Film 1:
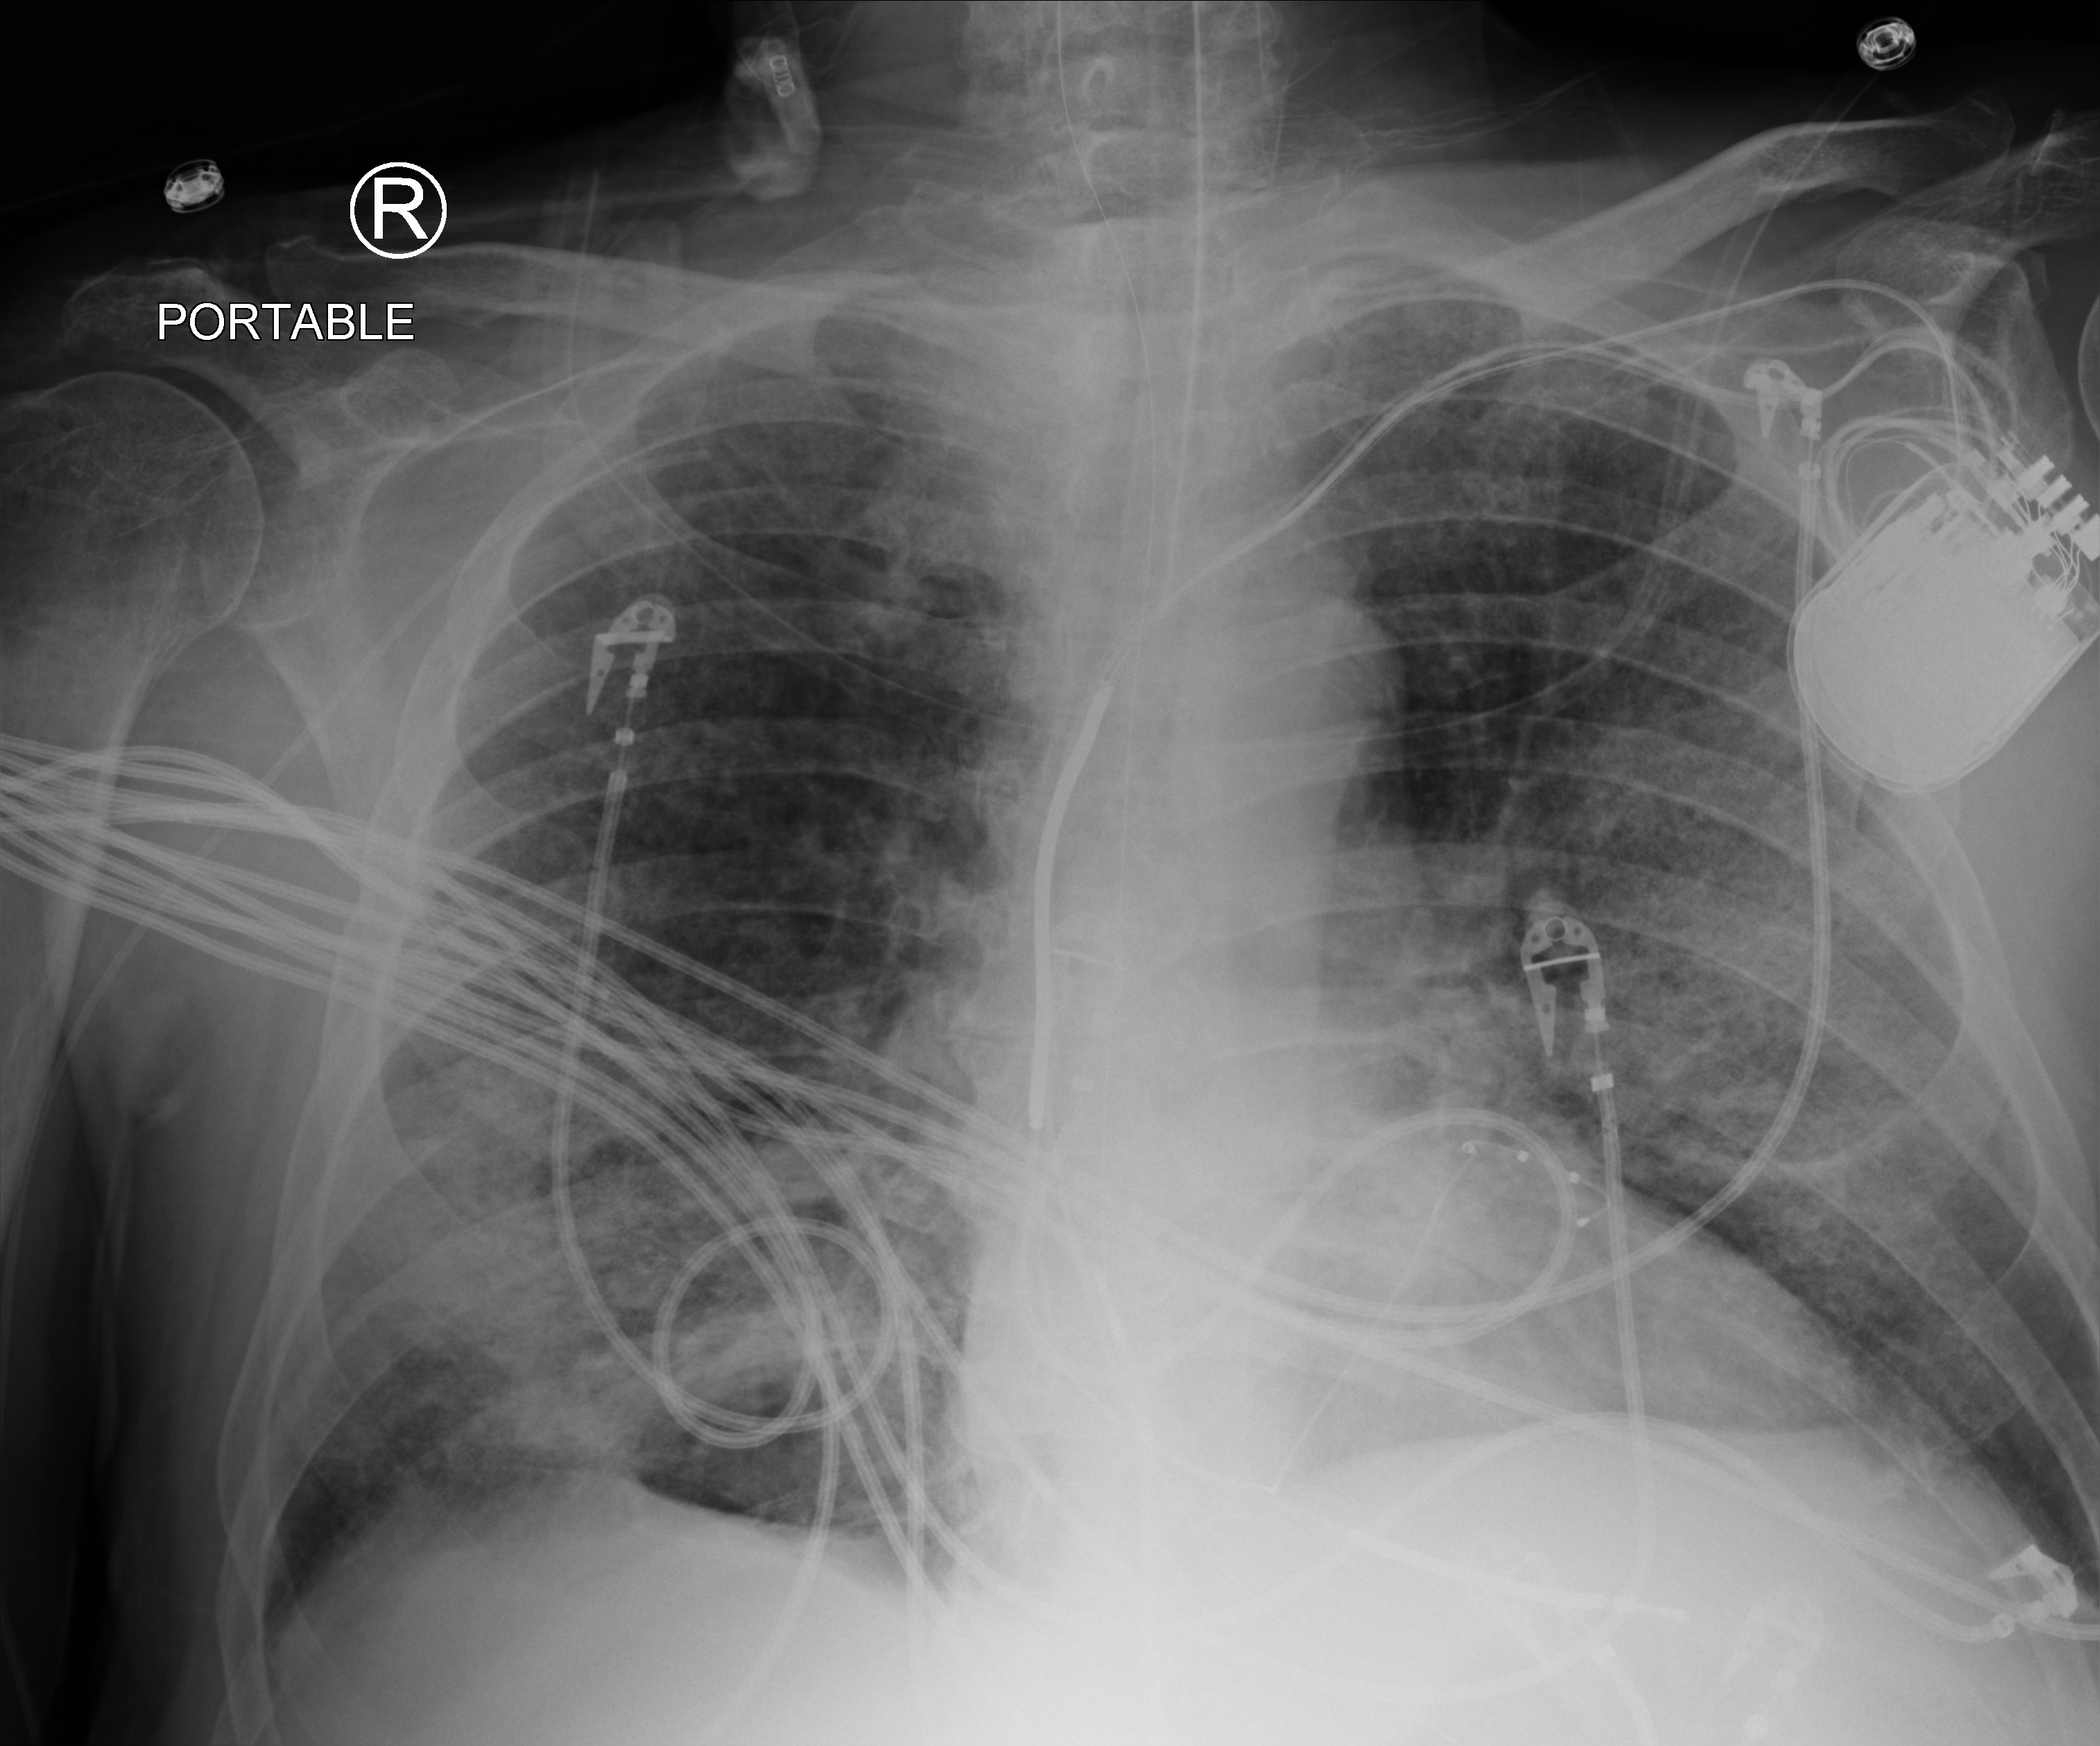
Chest X-ray, frontal view.
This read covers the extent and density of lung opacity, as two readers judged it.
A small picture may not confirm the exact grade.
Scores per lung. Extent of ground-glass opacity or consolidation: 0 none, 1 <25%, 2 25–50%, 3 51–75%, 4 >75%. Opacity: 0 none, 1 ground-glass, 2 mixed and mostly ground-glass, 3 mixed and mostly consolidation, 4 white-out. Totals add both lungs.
Reader 1: extent right 3, left 4 (total 7); opacity right 3, left 3 (total 6).
Reader 2: extent right 2, left 3 (total 5); opacity right 3, left 3 (total 6).
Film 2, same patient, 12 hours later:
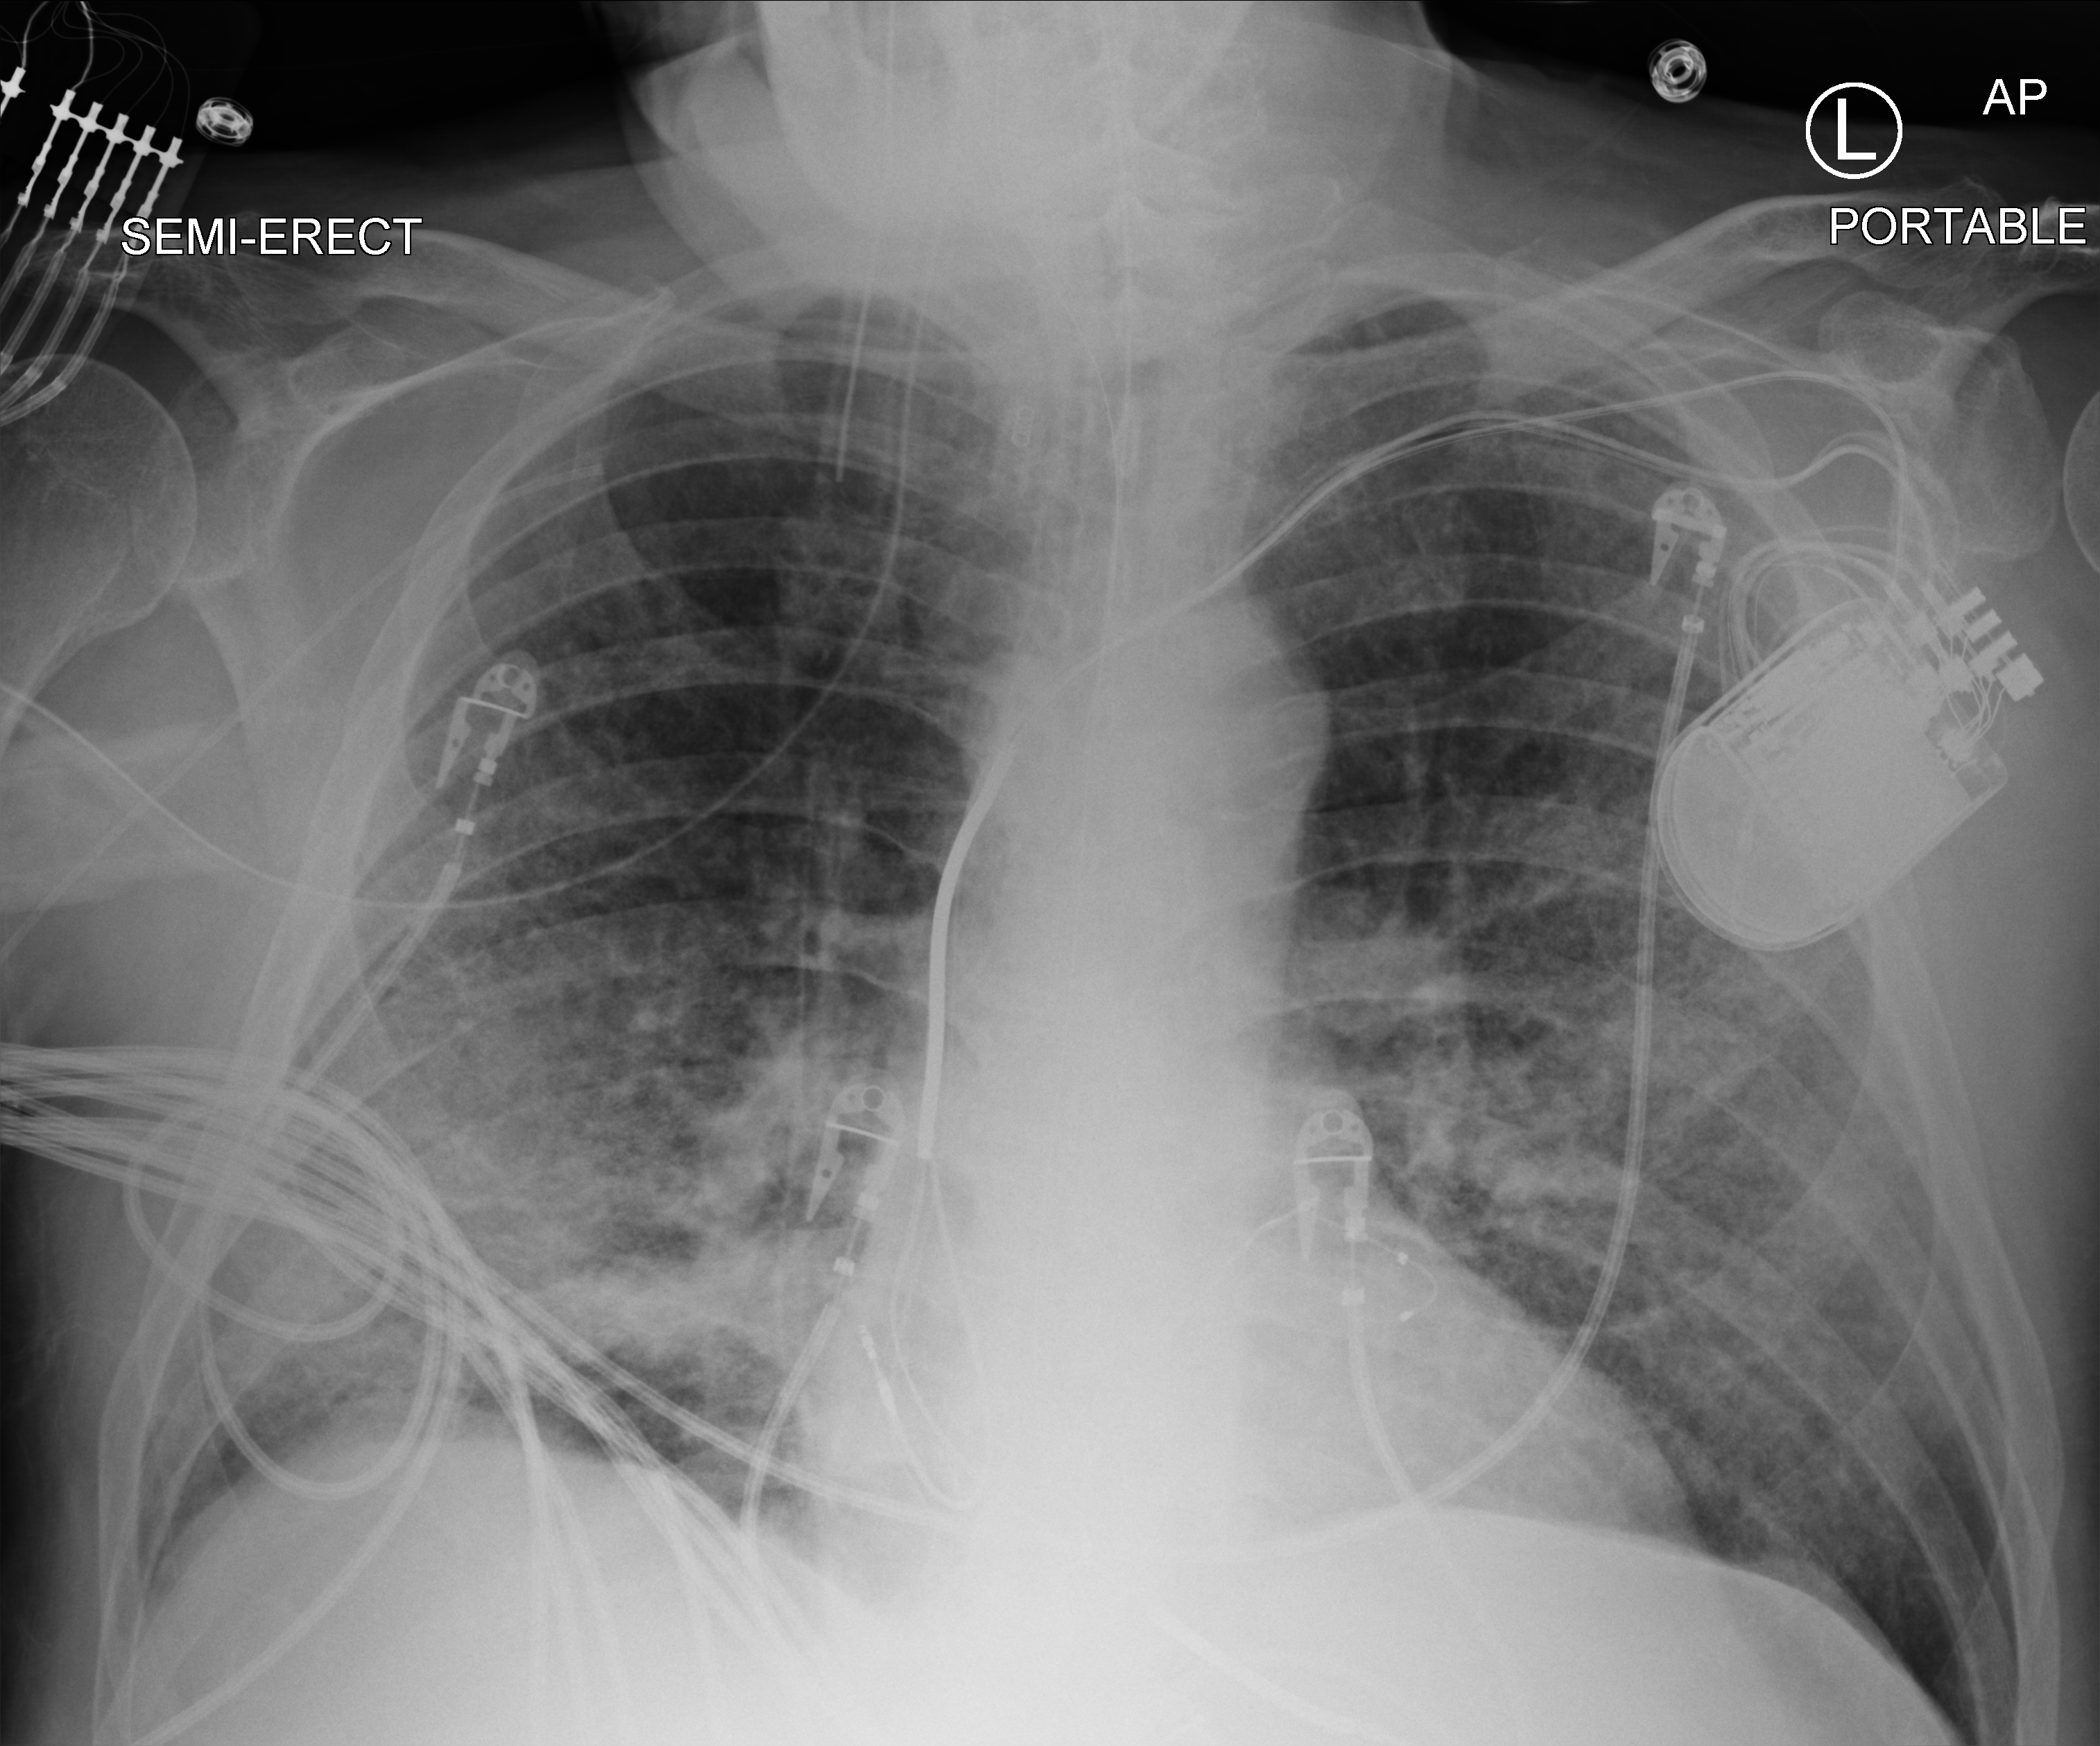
Reader 1: extent right 3, left 3 (total 6); opacity right 3, left 3 (total 6).
Reader 2: extent right 2, left 3 (total 5); opacity right 3, left 3 (total 6).
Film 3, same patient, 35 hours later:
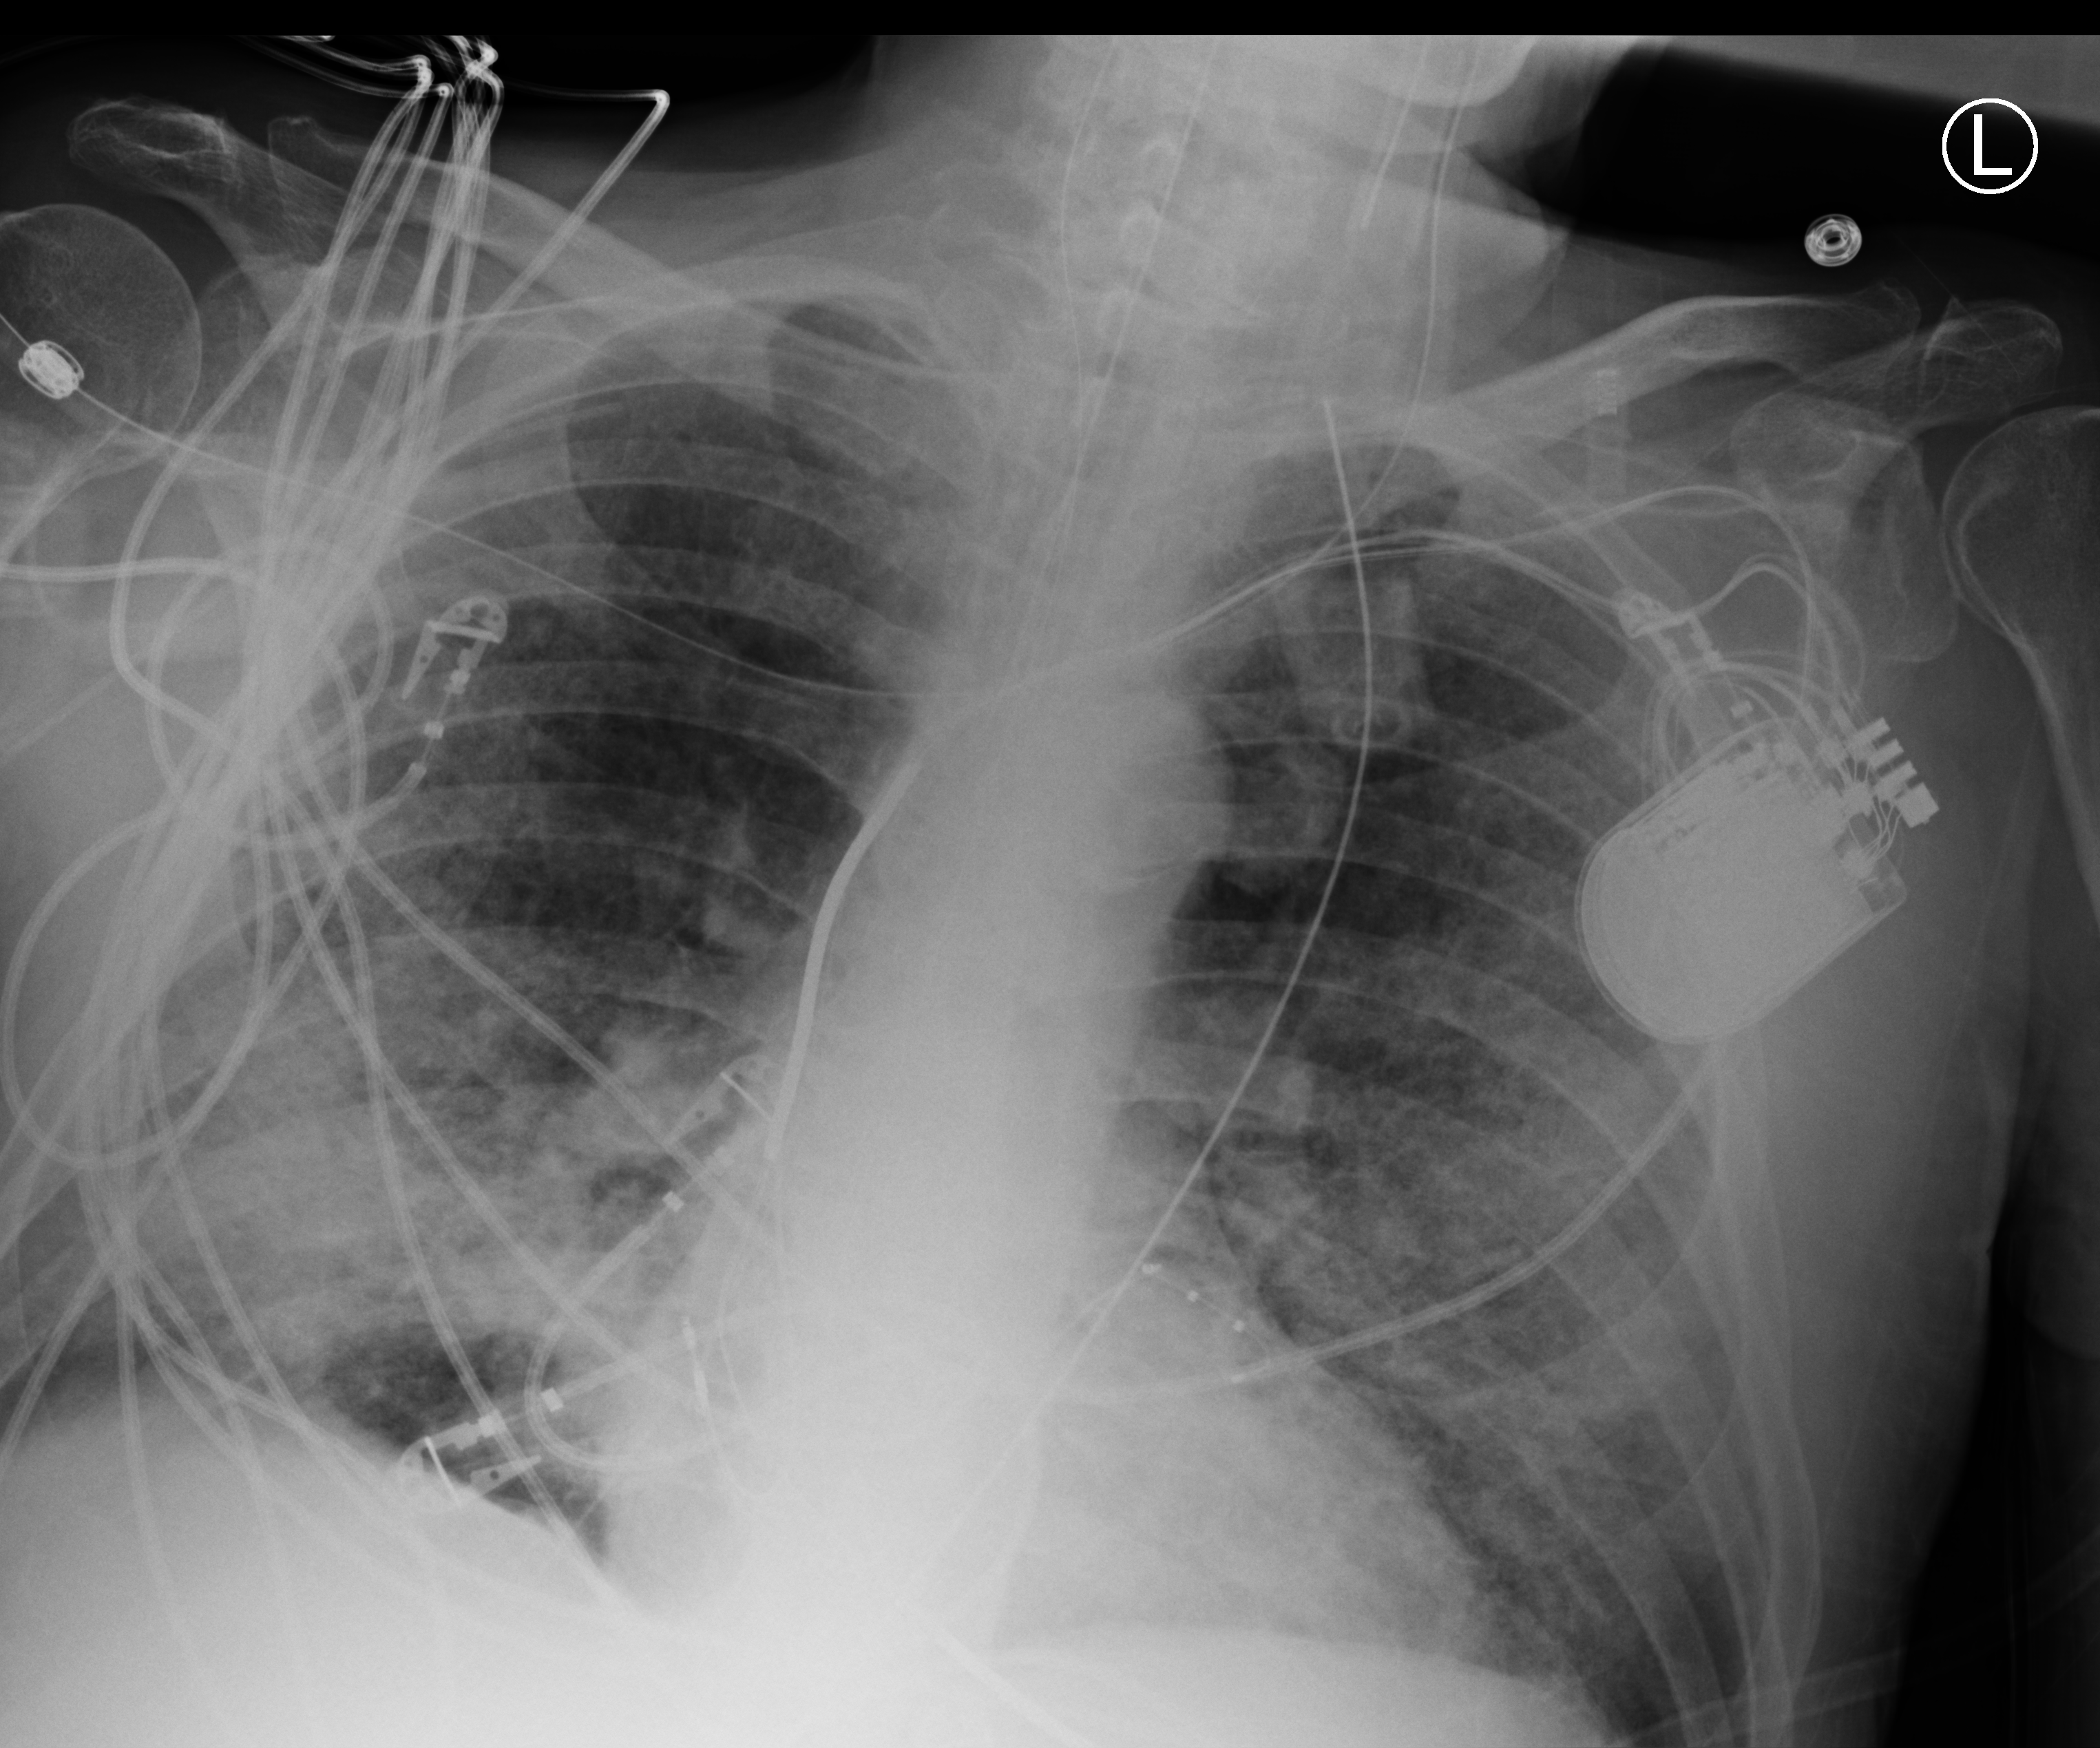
Reader 1: extent right 3, left 3 (total 6); opacity right 3, left 2 (total 5).
Reader 2: extent right 2, left 3 (total 5); opacity right 3, left 2 (total 5).
Mean total extent fell from 6 of 8 on the first film to 5.5 on the last.